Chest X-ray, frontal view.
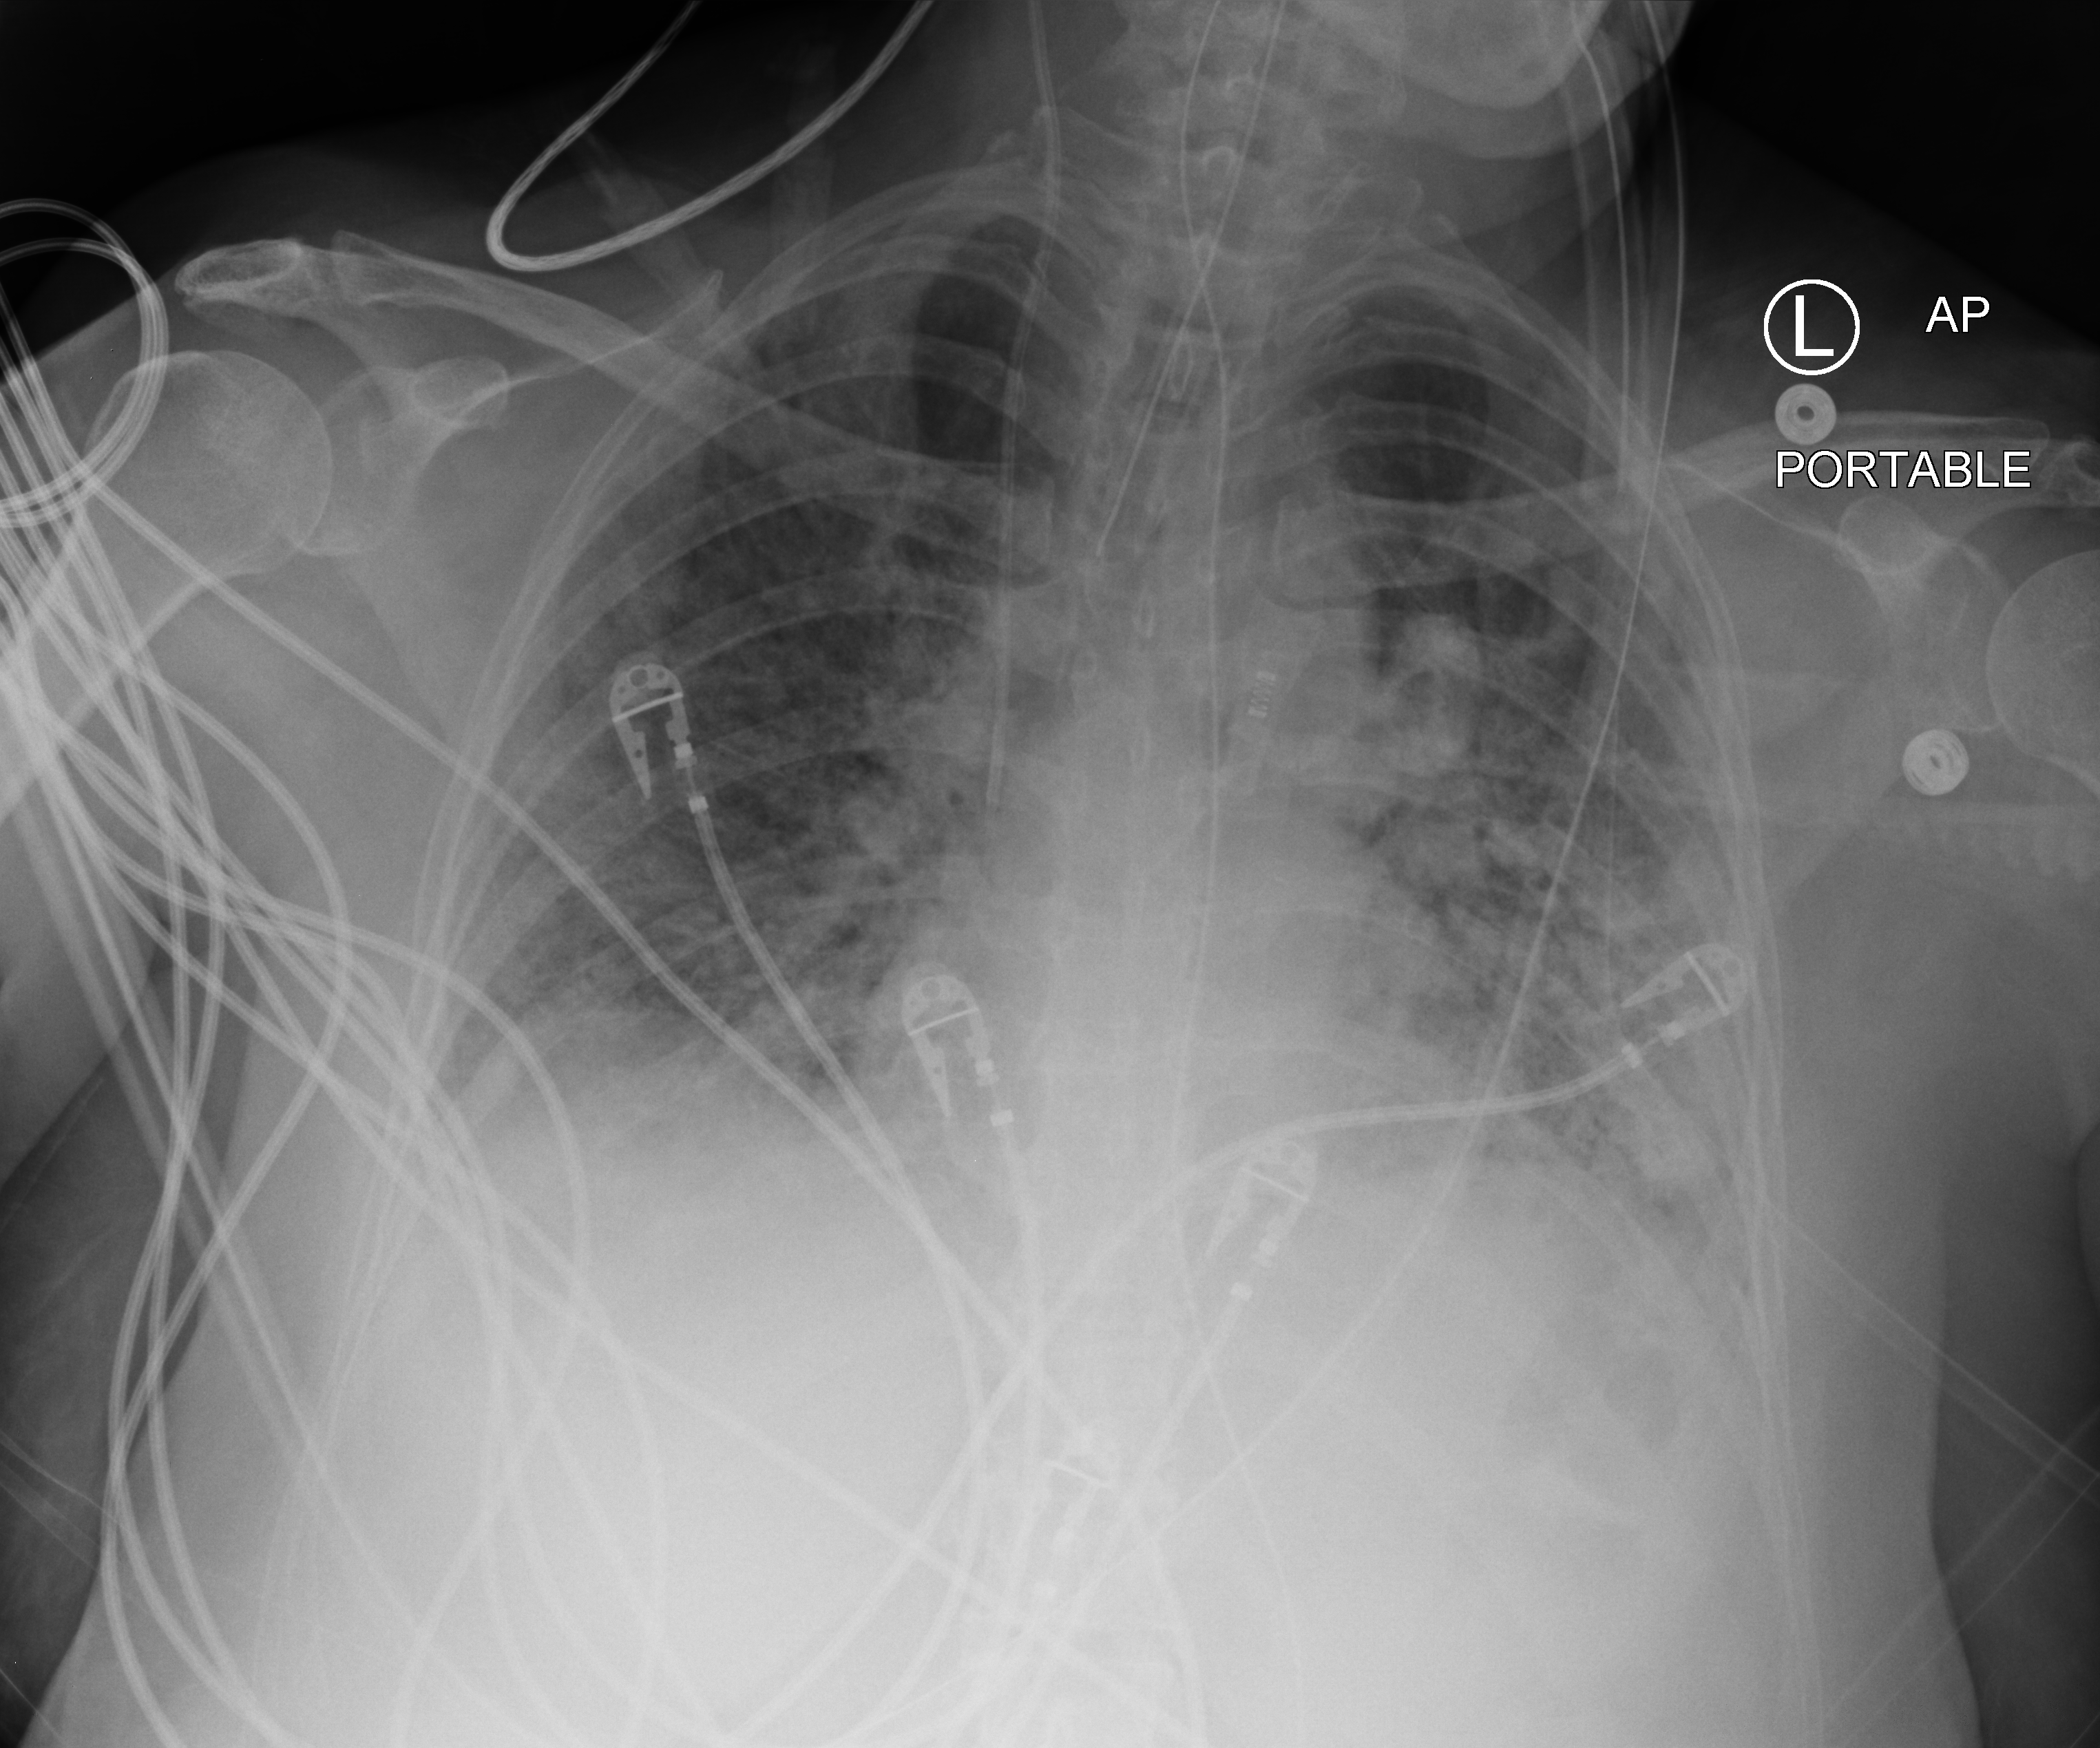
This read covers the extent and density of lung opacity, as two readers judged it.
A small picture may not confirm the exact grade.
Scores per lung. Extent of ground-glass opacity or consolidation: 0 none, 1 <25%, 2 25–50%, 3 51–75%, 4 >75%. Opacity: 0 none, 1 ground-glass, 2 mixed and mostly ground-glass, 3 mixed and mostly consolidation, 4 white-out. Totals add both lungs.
Reader 1: extent right 4, left 2 (total 6); opacity right 1, left 2 (total 3).
Reader 2: extent right 4, left 4 (total 8); opacity right 2, left 3 (total 5).